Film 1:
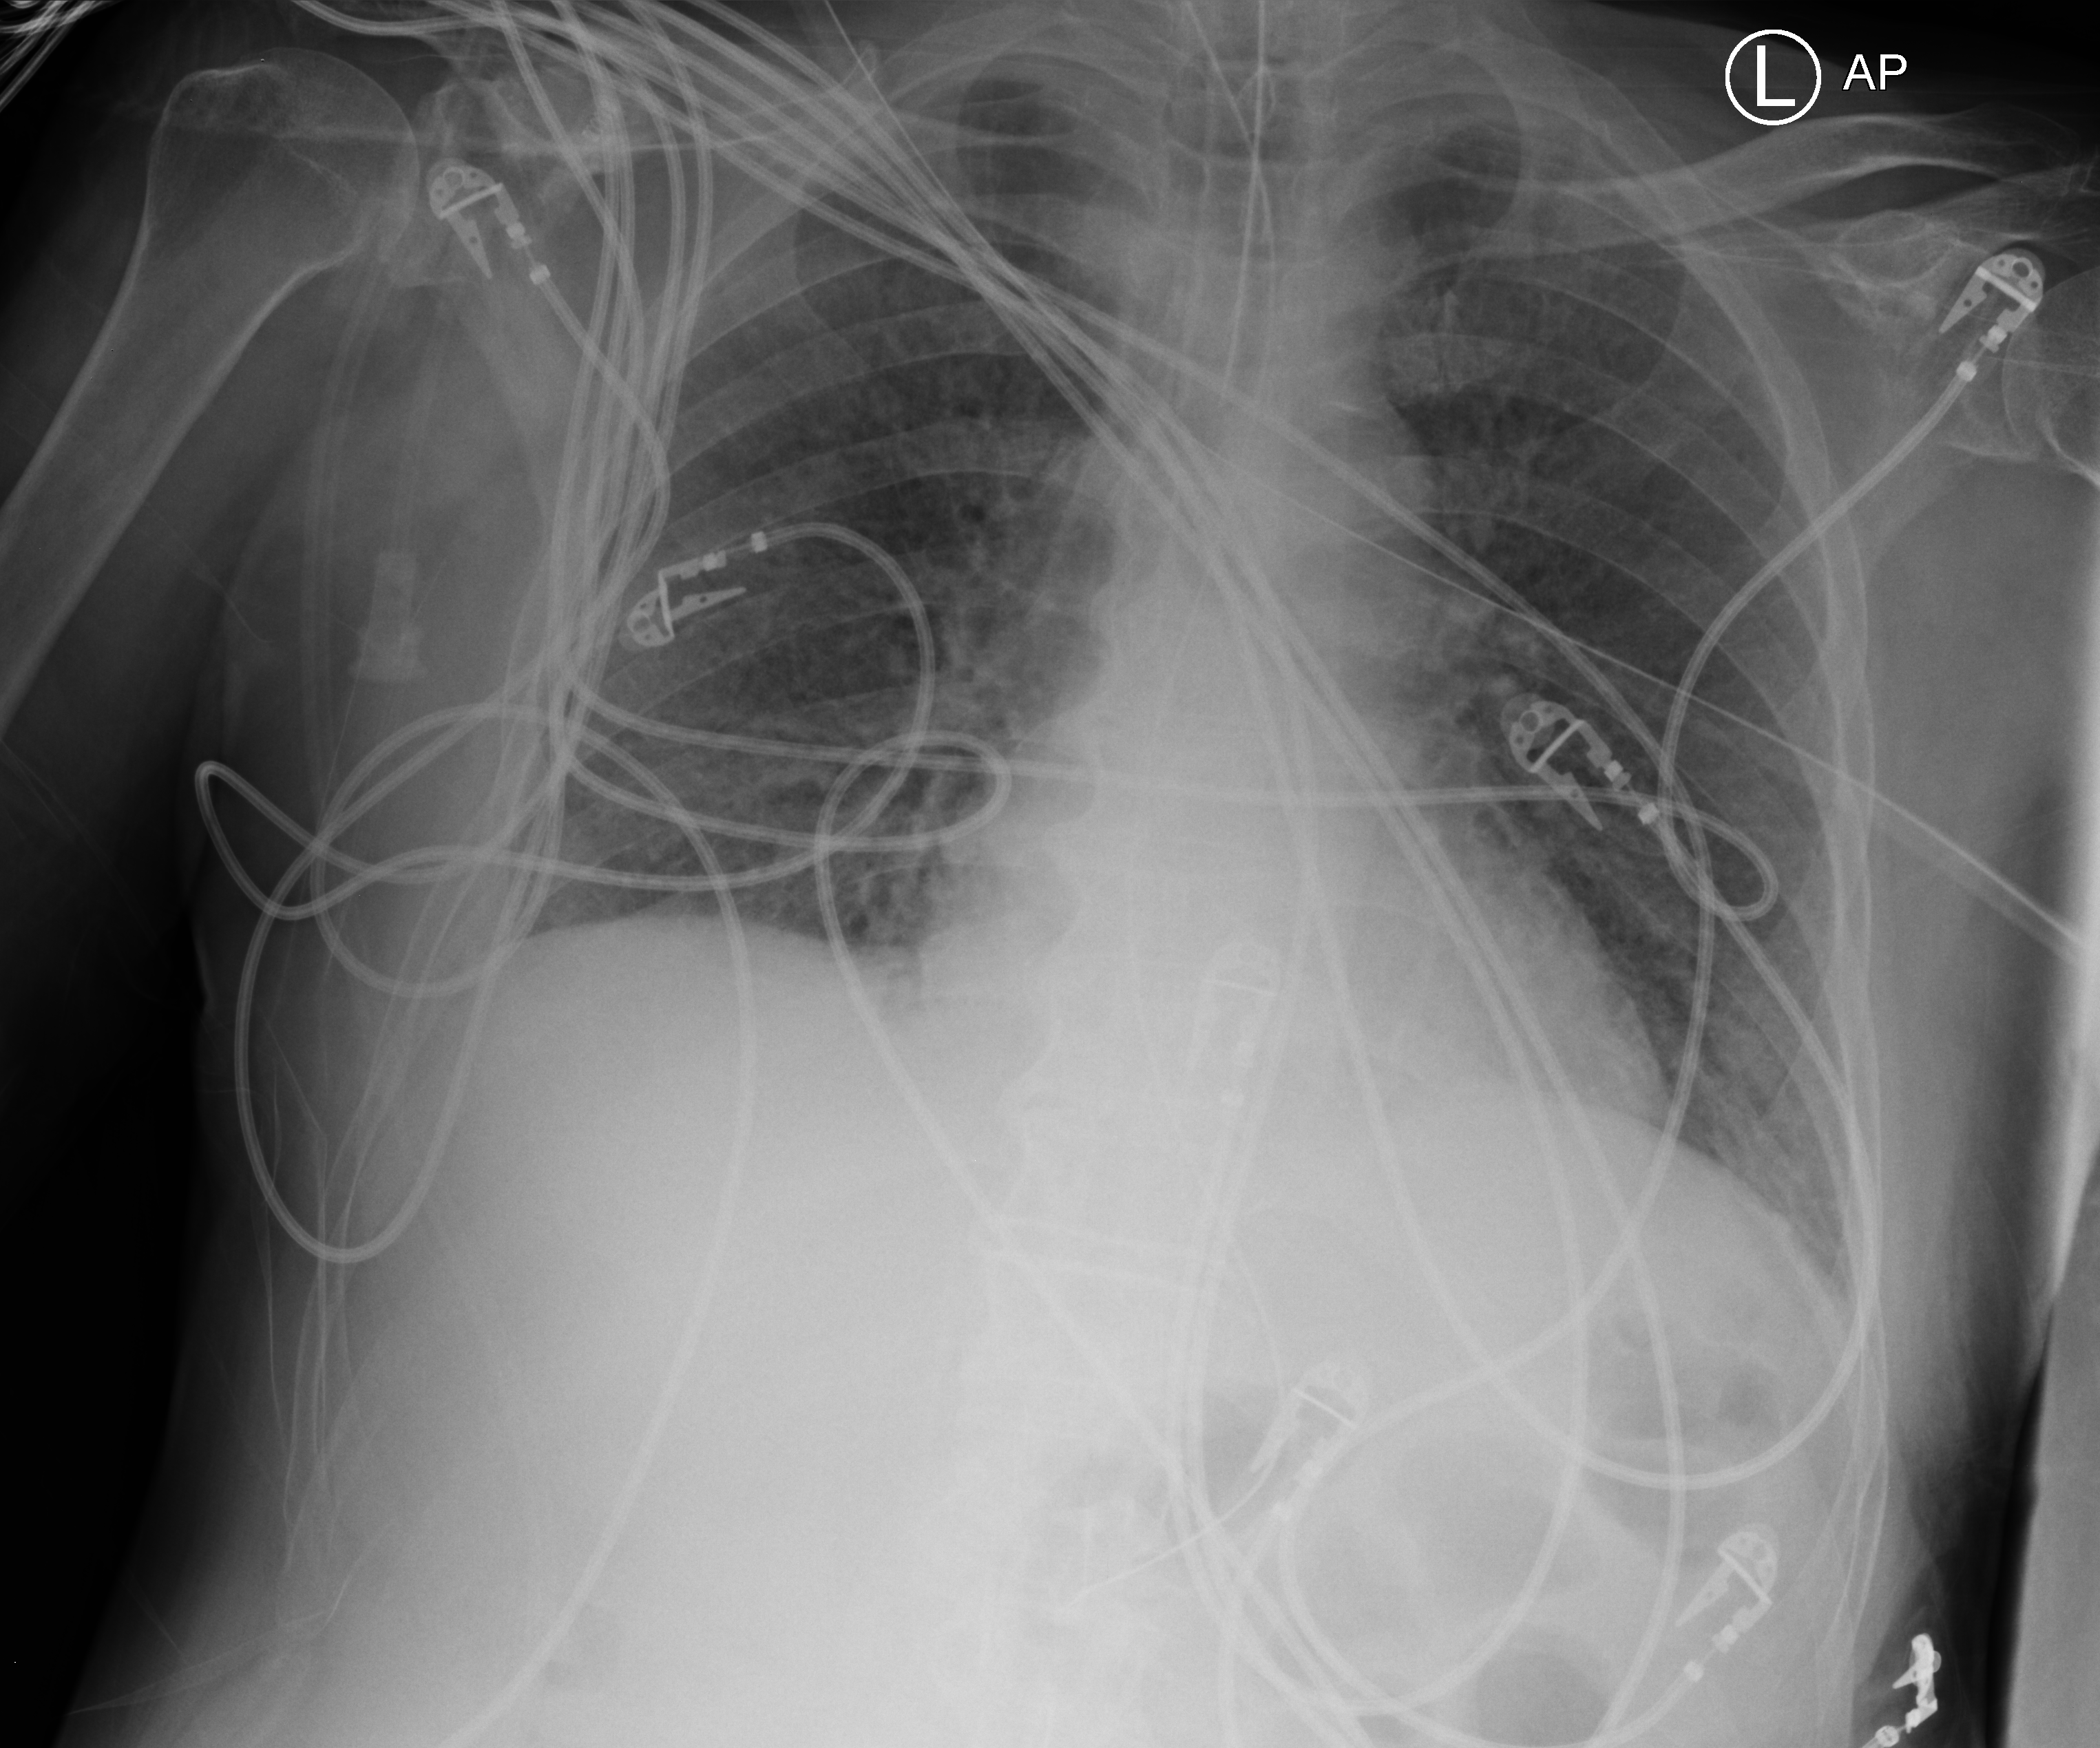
Frontal chest film.
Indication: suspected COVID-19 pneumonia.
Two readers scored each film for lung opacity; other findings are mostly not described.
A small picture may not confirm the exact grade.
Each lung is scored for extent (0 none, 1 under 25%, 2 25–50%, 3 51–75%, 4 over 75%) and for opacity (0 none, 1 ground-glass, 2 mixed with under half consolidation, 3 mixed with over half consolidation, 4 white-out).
Reader 1: extent right 1, left 1 (total 2); opacity right 1, left 1 (total 2).
Reader 2: extent right 1, left 1 (total 2); opacity right 1, left 1 (total 2).
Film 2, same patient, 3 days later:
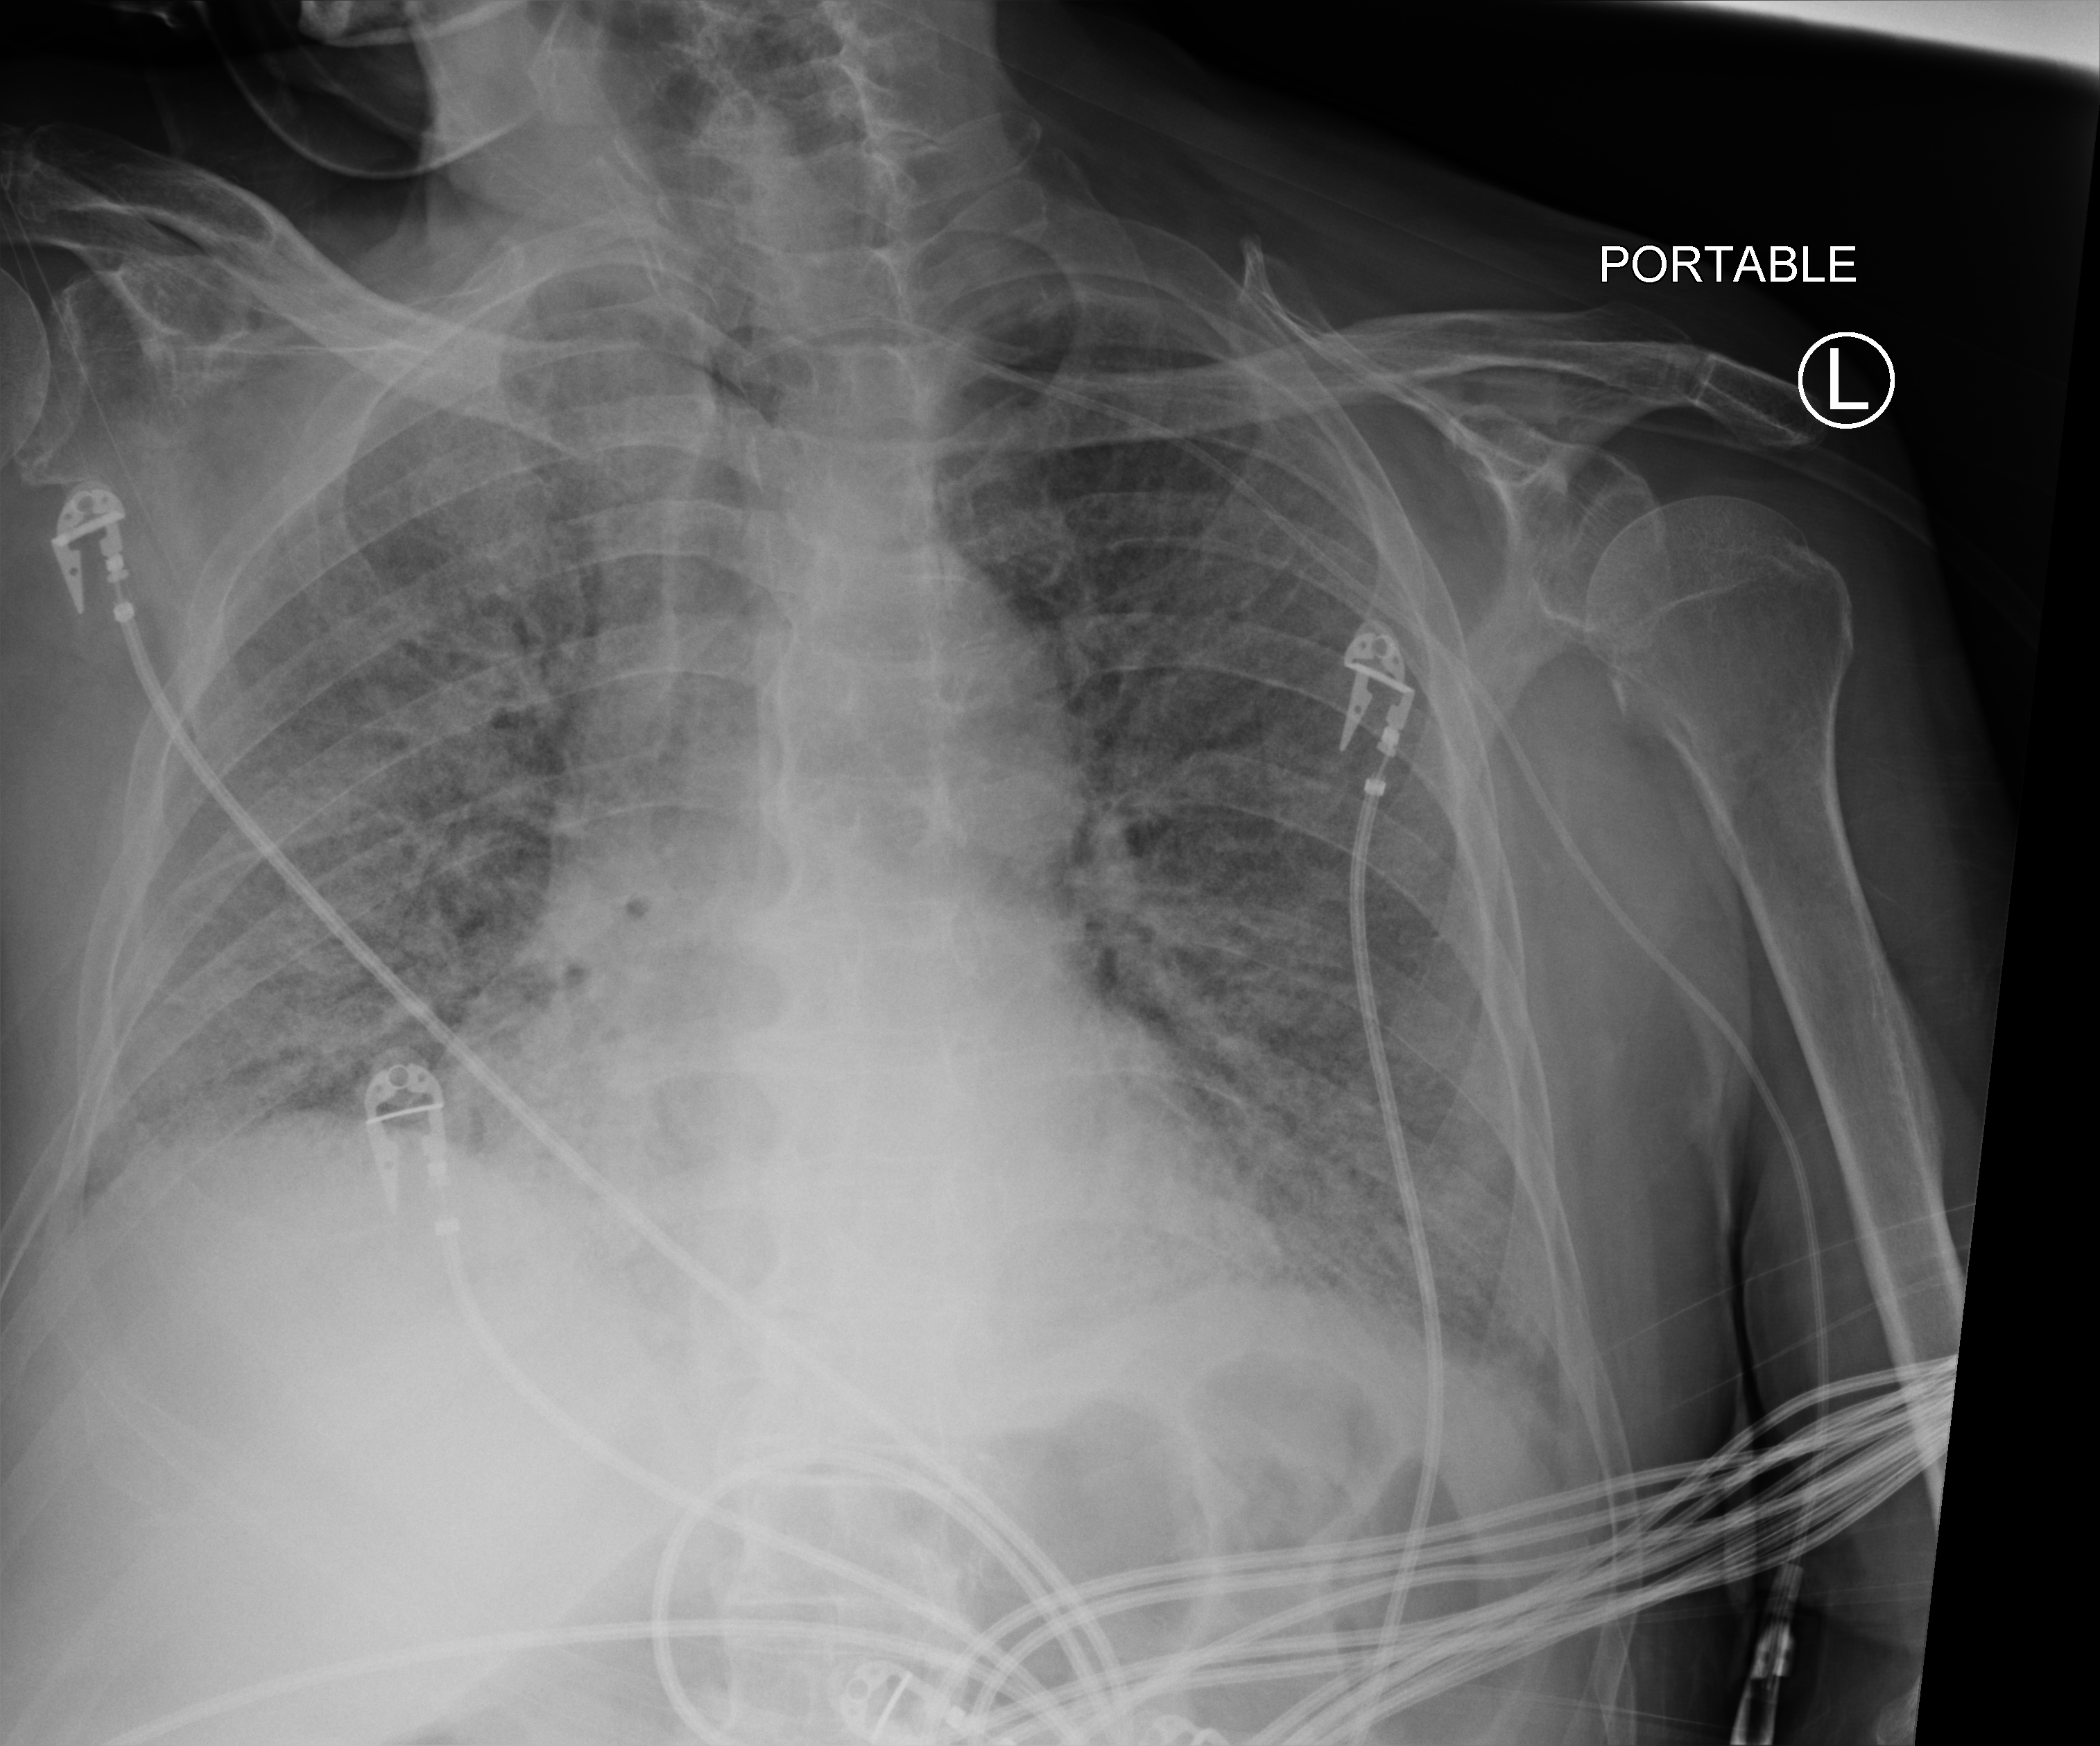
Reader 1: extent right 3, left 3 (total 6); opacity right 1, left 1 (total 2).
Reader 2: extent right 4, left 4 (total 8); opacity right 2, left 2 (total 4).
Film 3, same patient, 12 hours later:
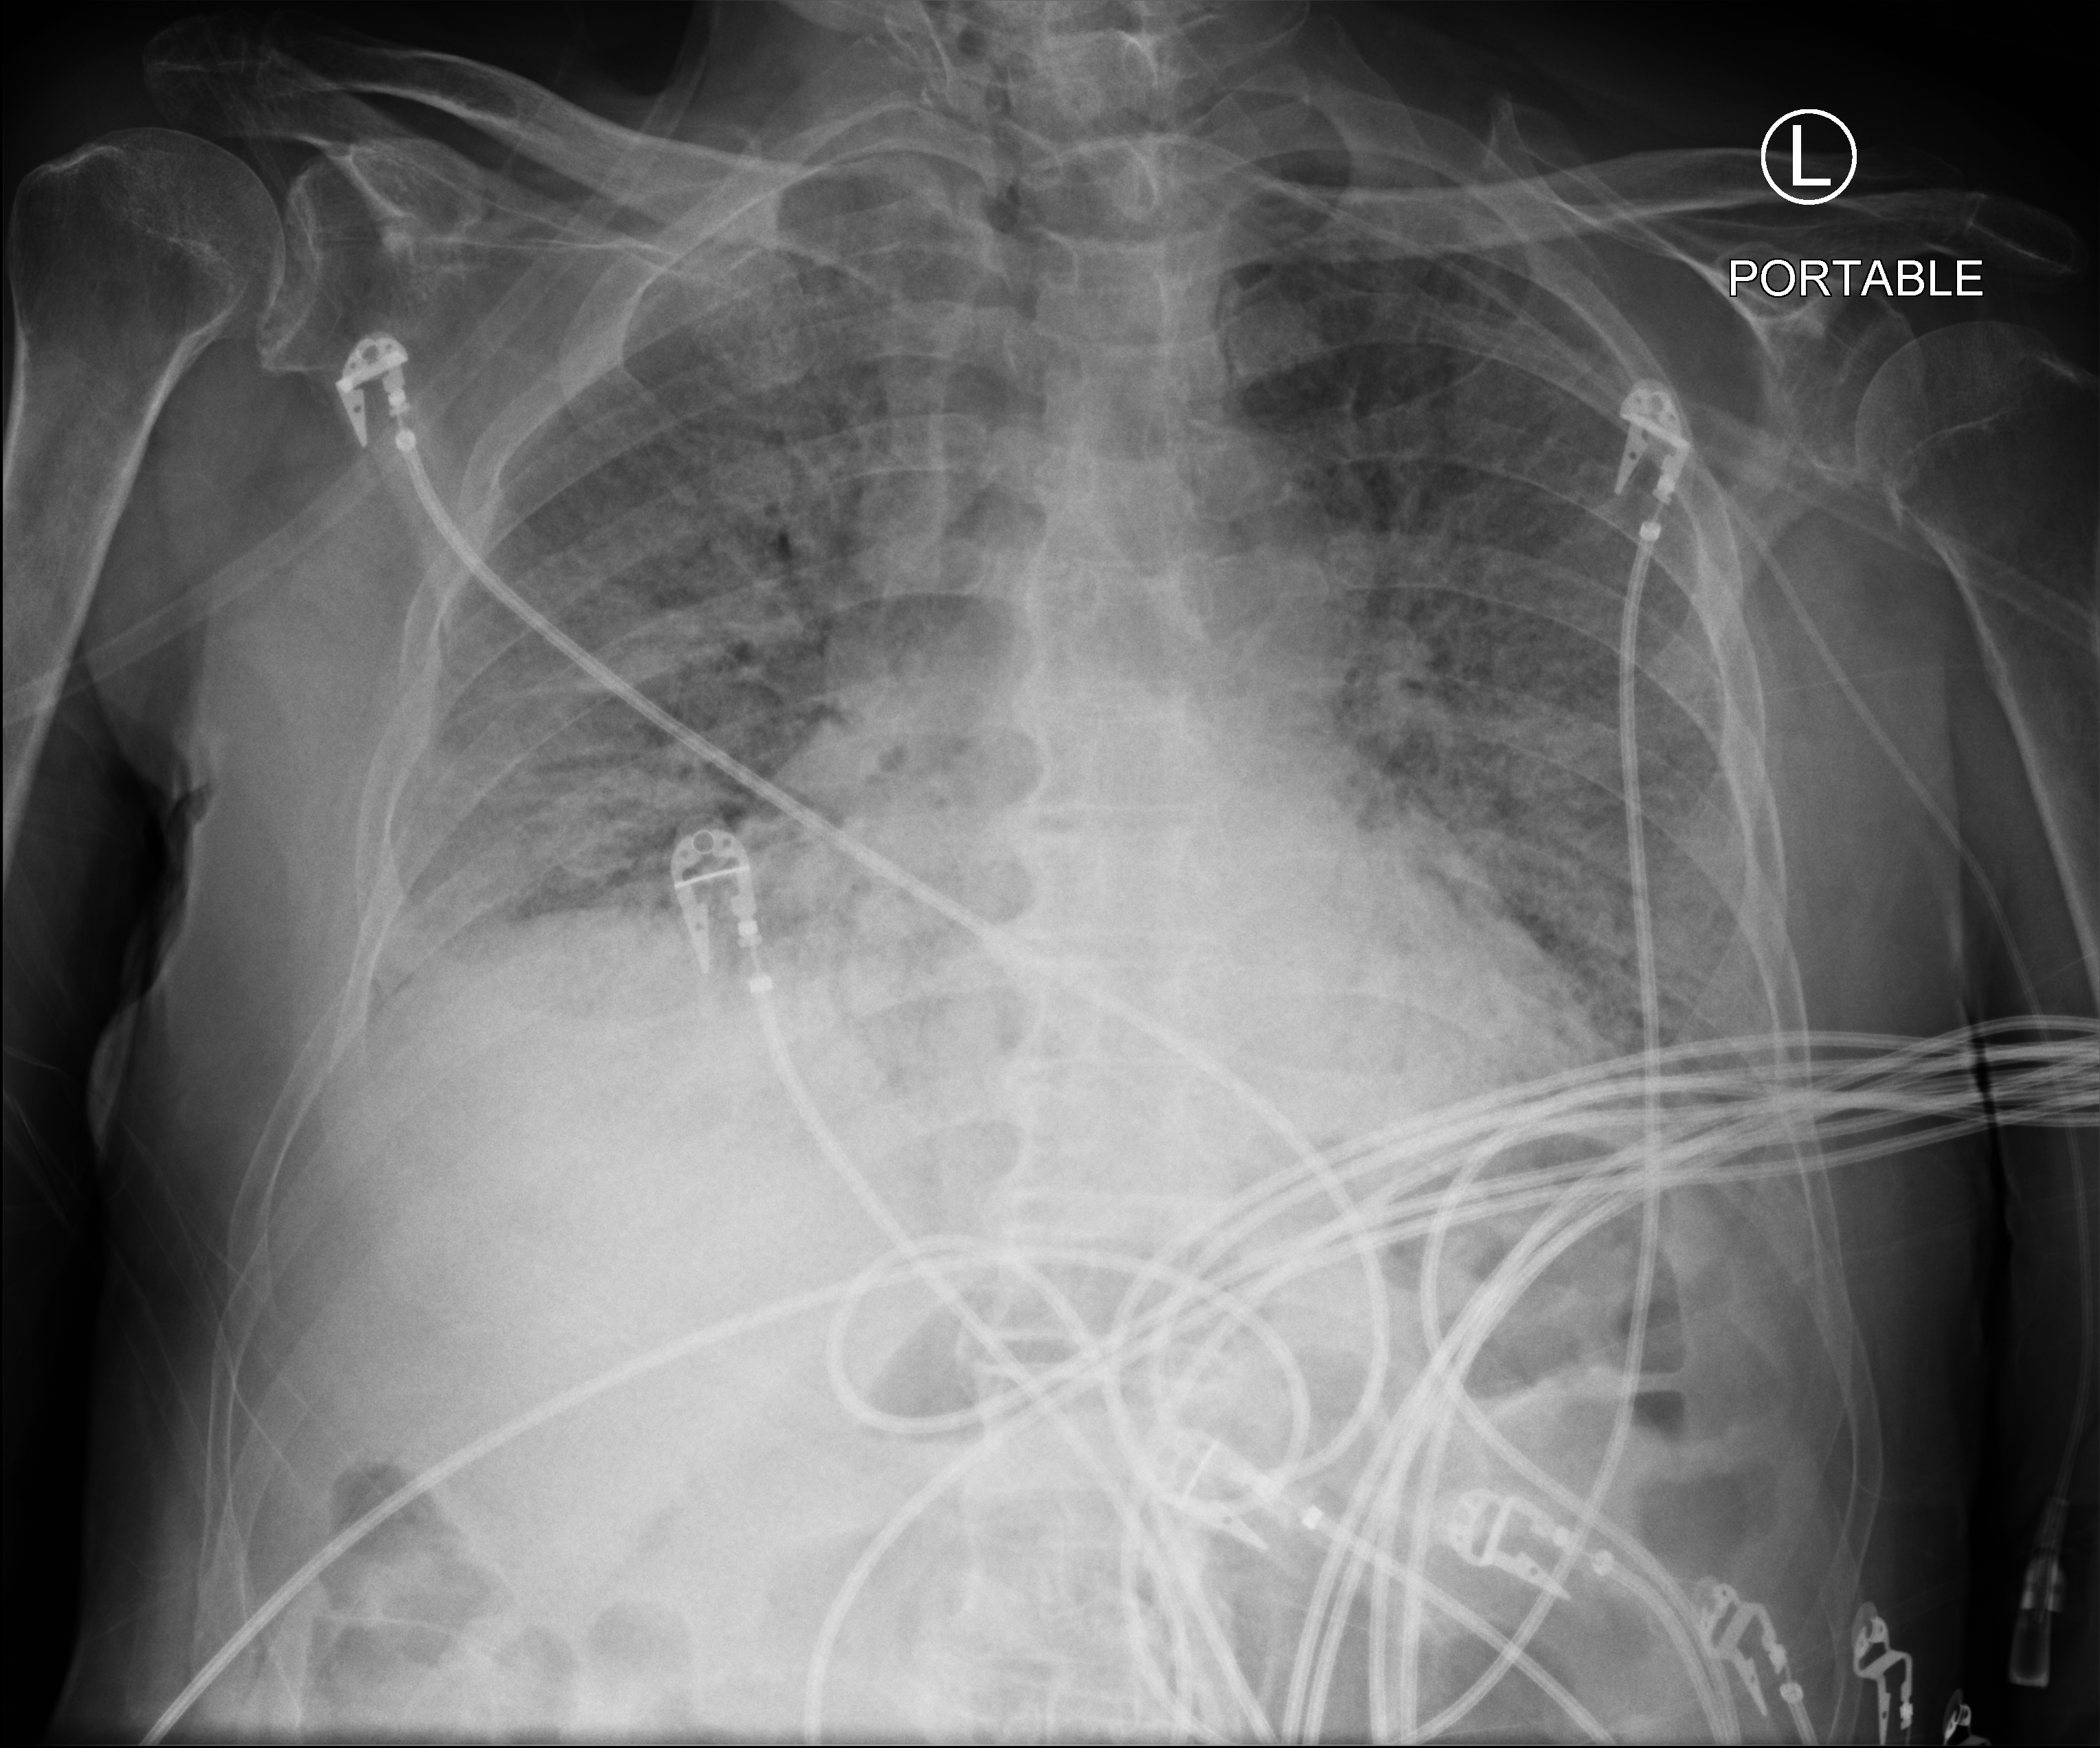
Reader 1: extent right 4, left 3 (total 7); opacity right 3, left 3 (total 6).
Reader 2: extent right 4, left 4 (total 8); opacity right 2, left 2 (total 4).
Mean total extent rose from 2 of 8 on the first film to 7.5 on the last.